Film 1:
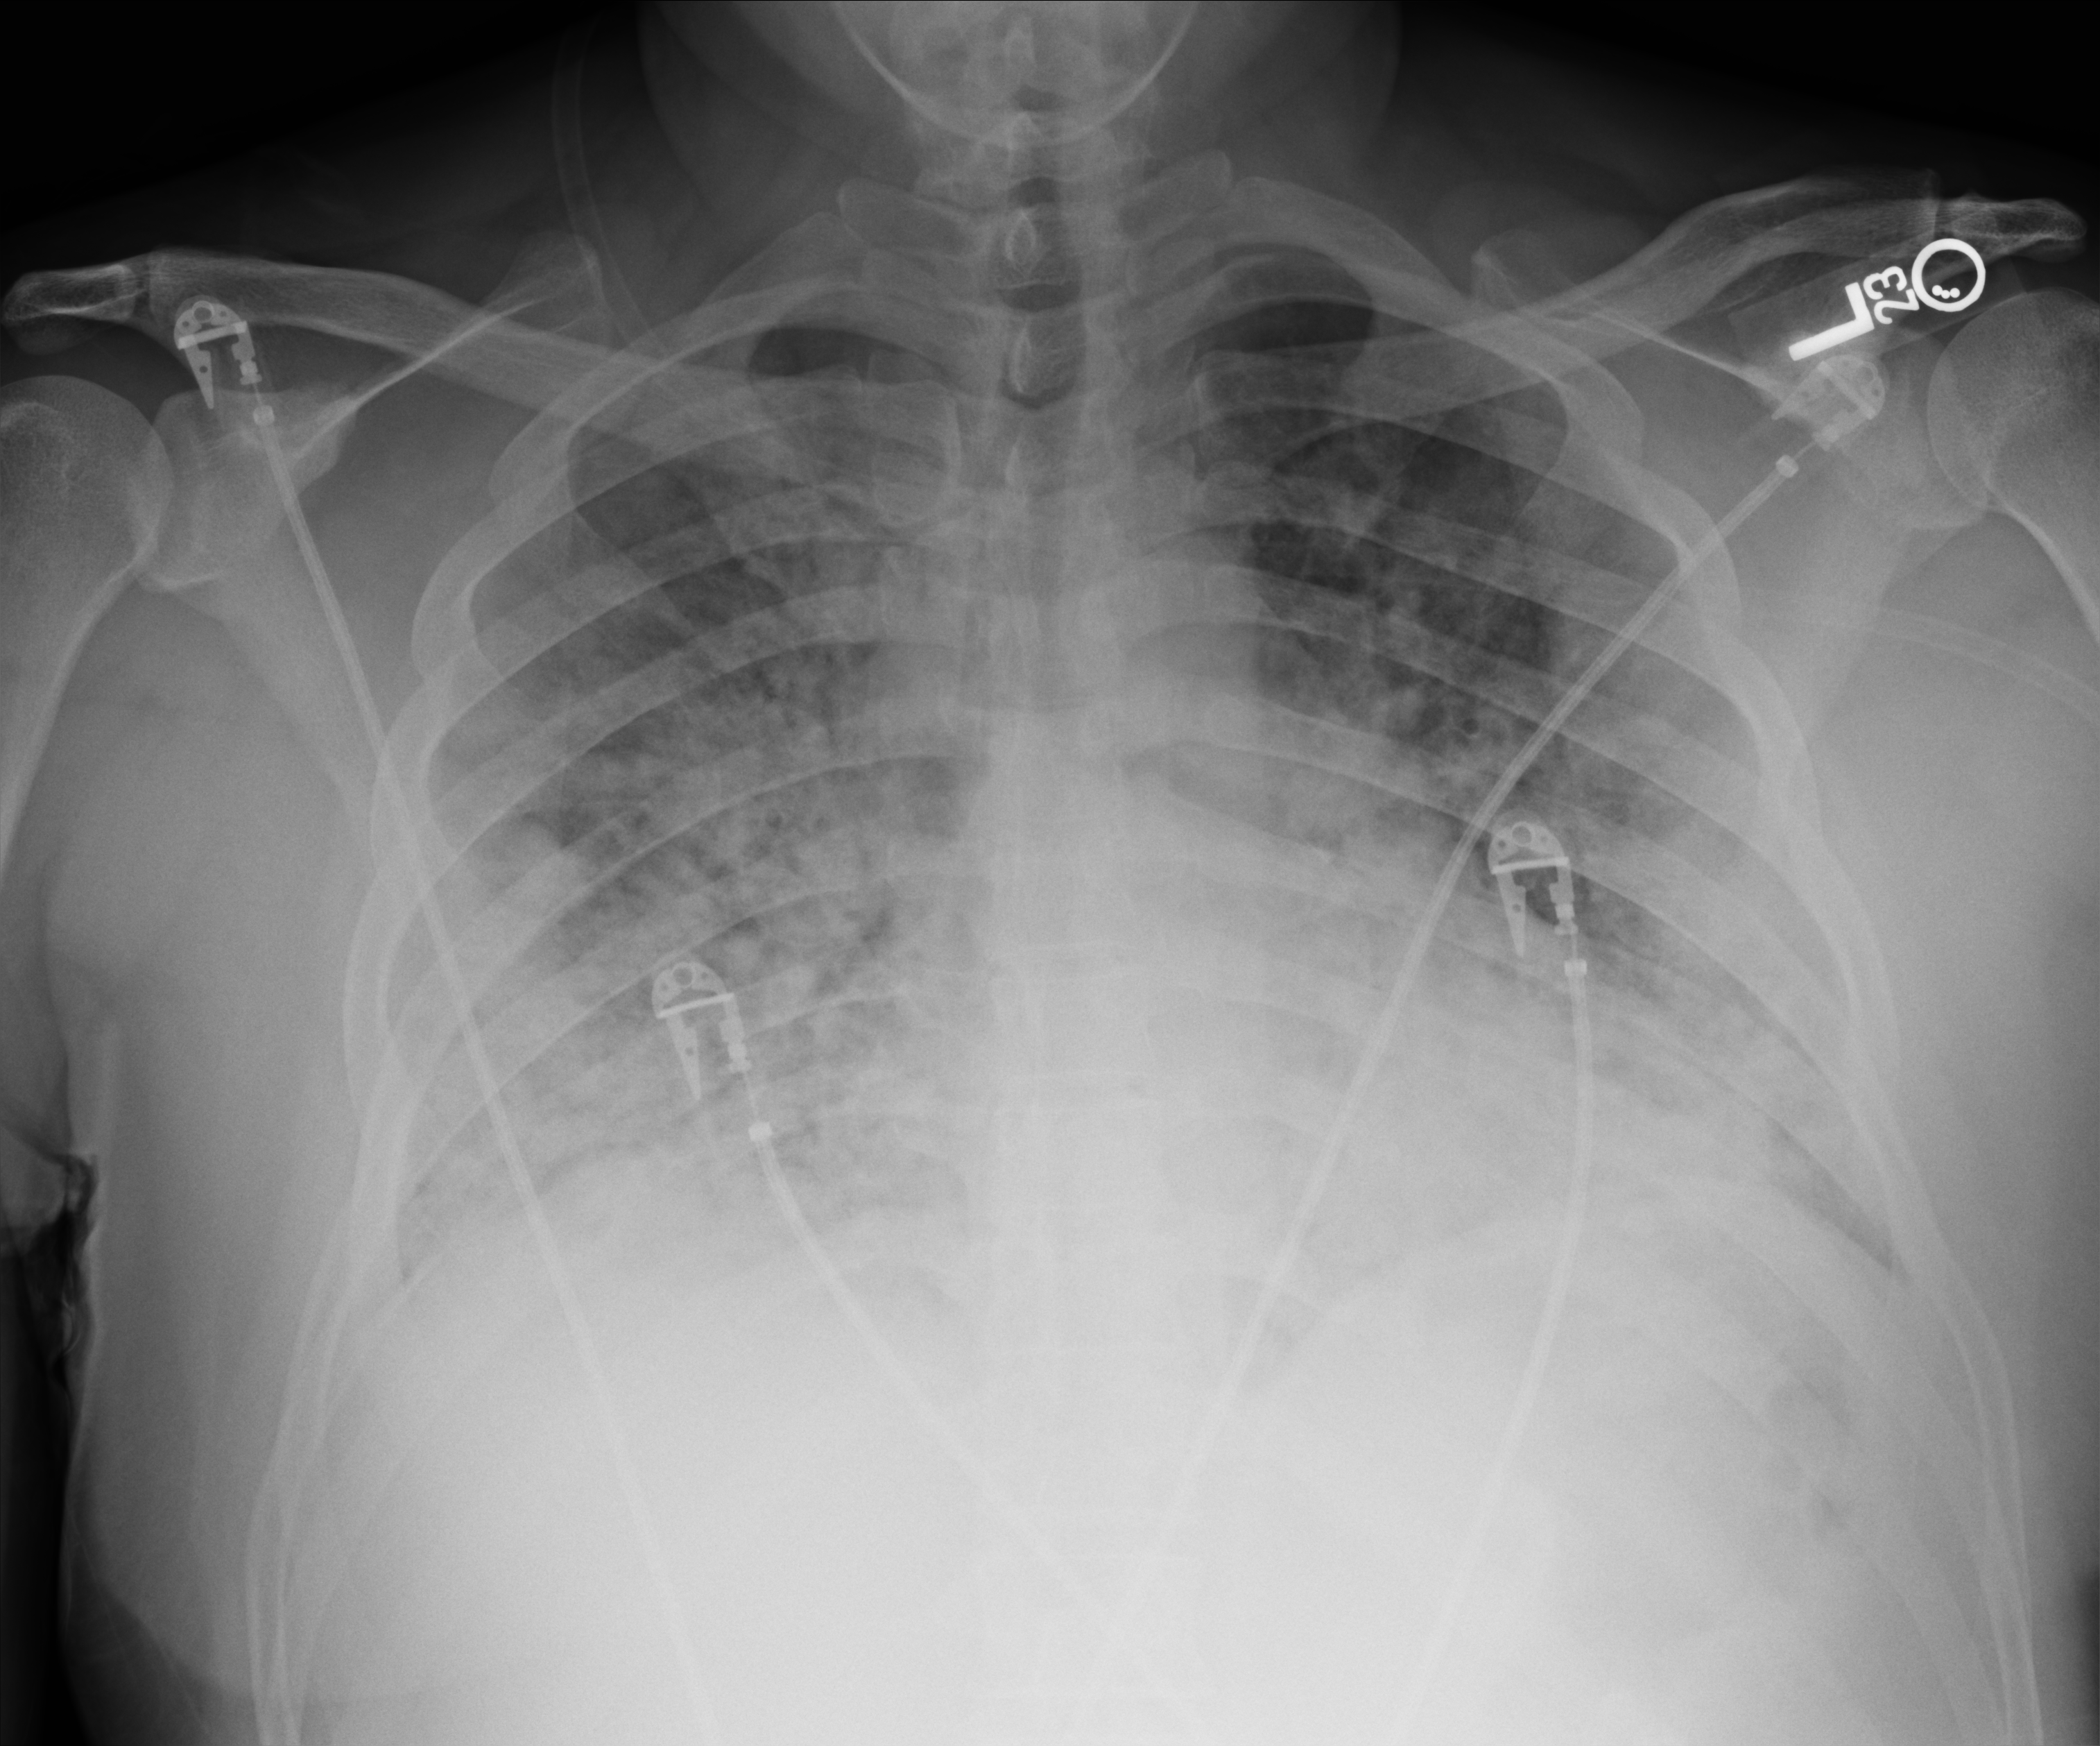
Chest X-ray, frontal view.
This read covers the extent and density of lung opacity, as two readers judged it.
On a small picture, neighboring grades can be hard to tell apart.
Right lung: mixed opacity, mostly consolidation, involving over 75%. Left lung: mixed opacity, mostly ground-glass, involving 51–100% (readers differ).
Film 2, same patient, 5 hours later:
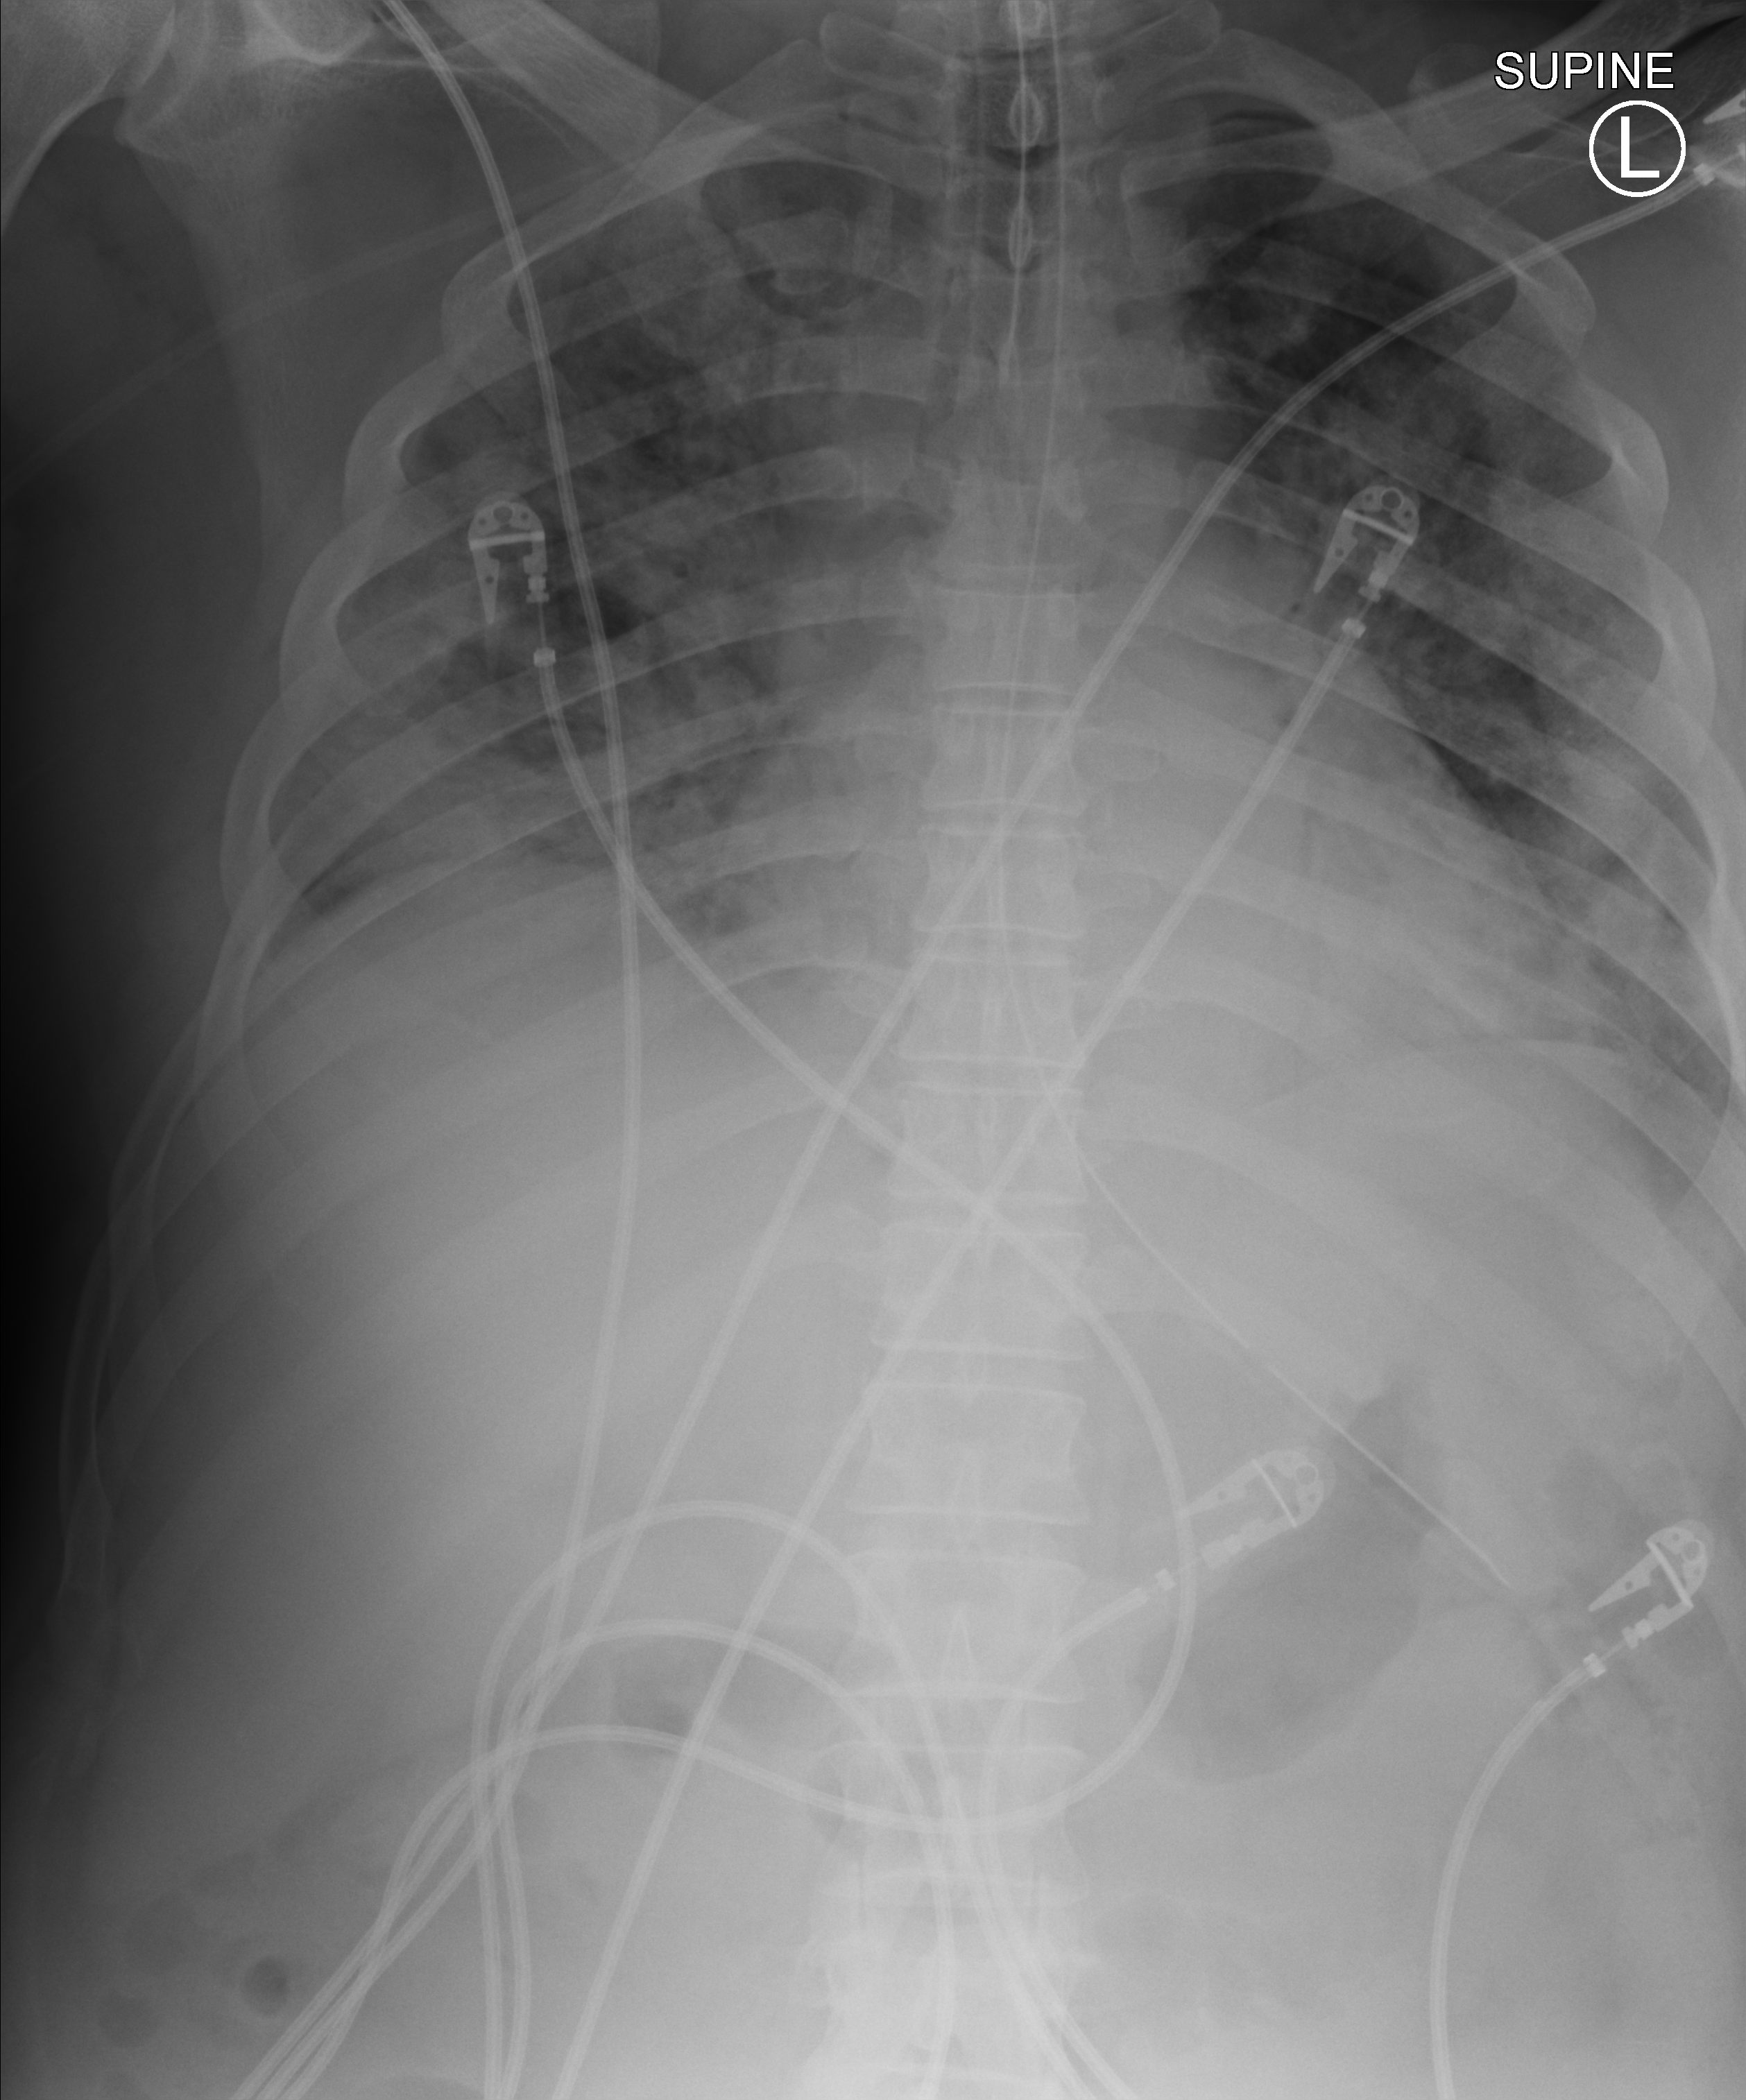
Right lung: mixed opacity, mostly consolidation, involving over 75%. Left lung: mixed opacity, mostly ground-glass, involving over 75%.
Note: nasogastric tube present.
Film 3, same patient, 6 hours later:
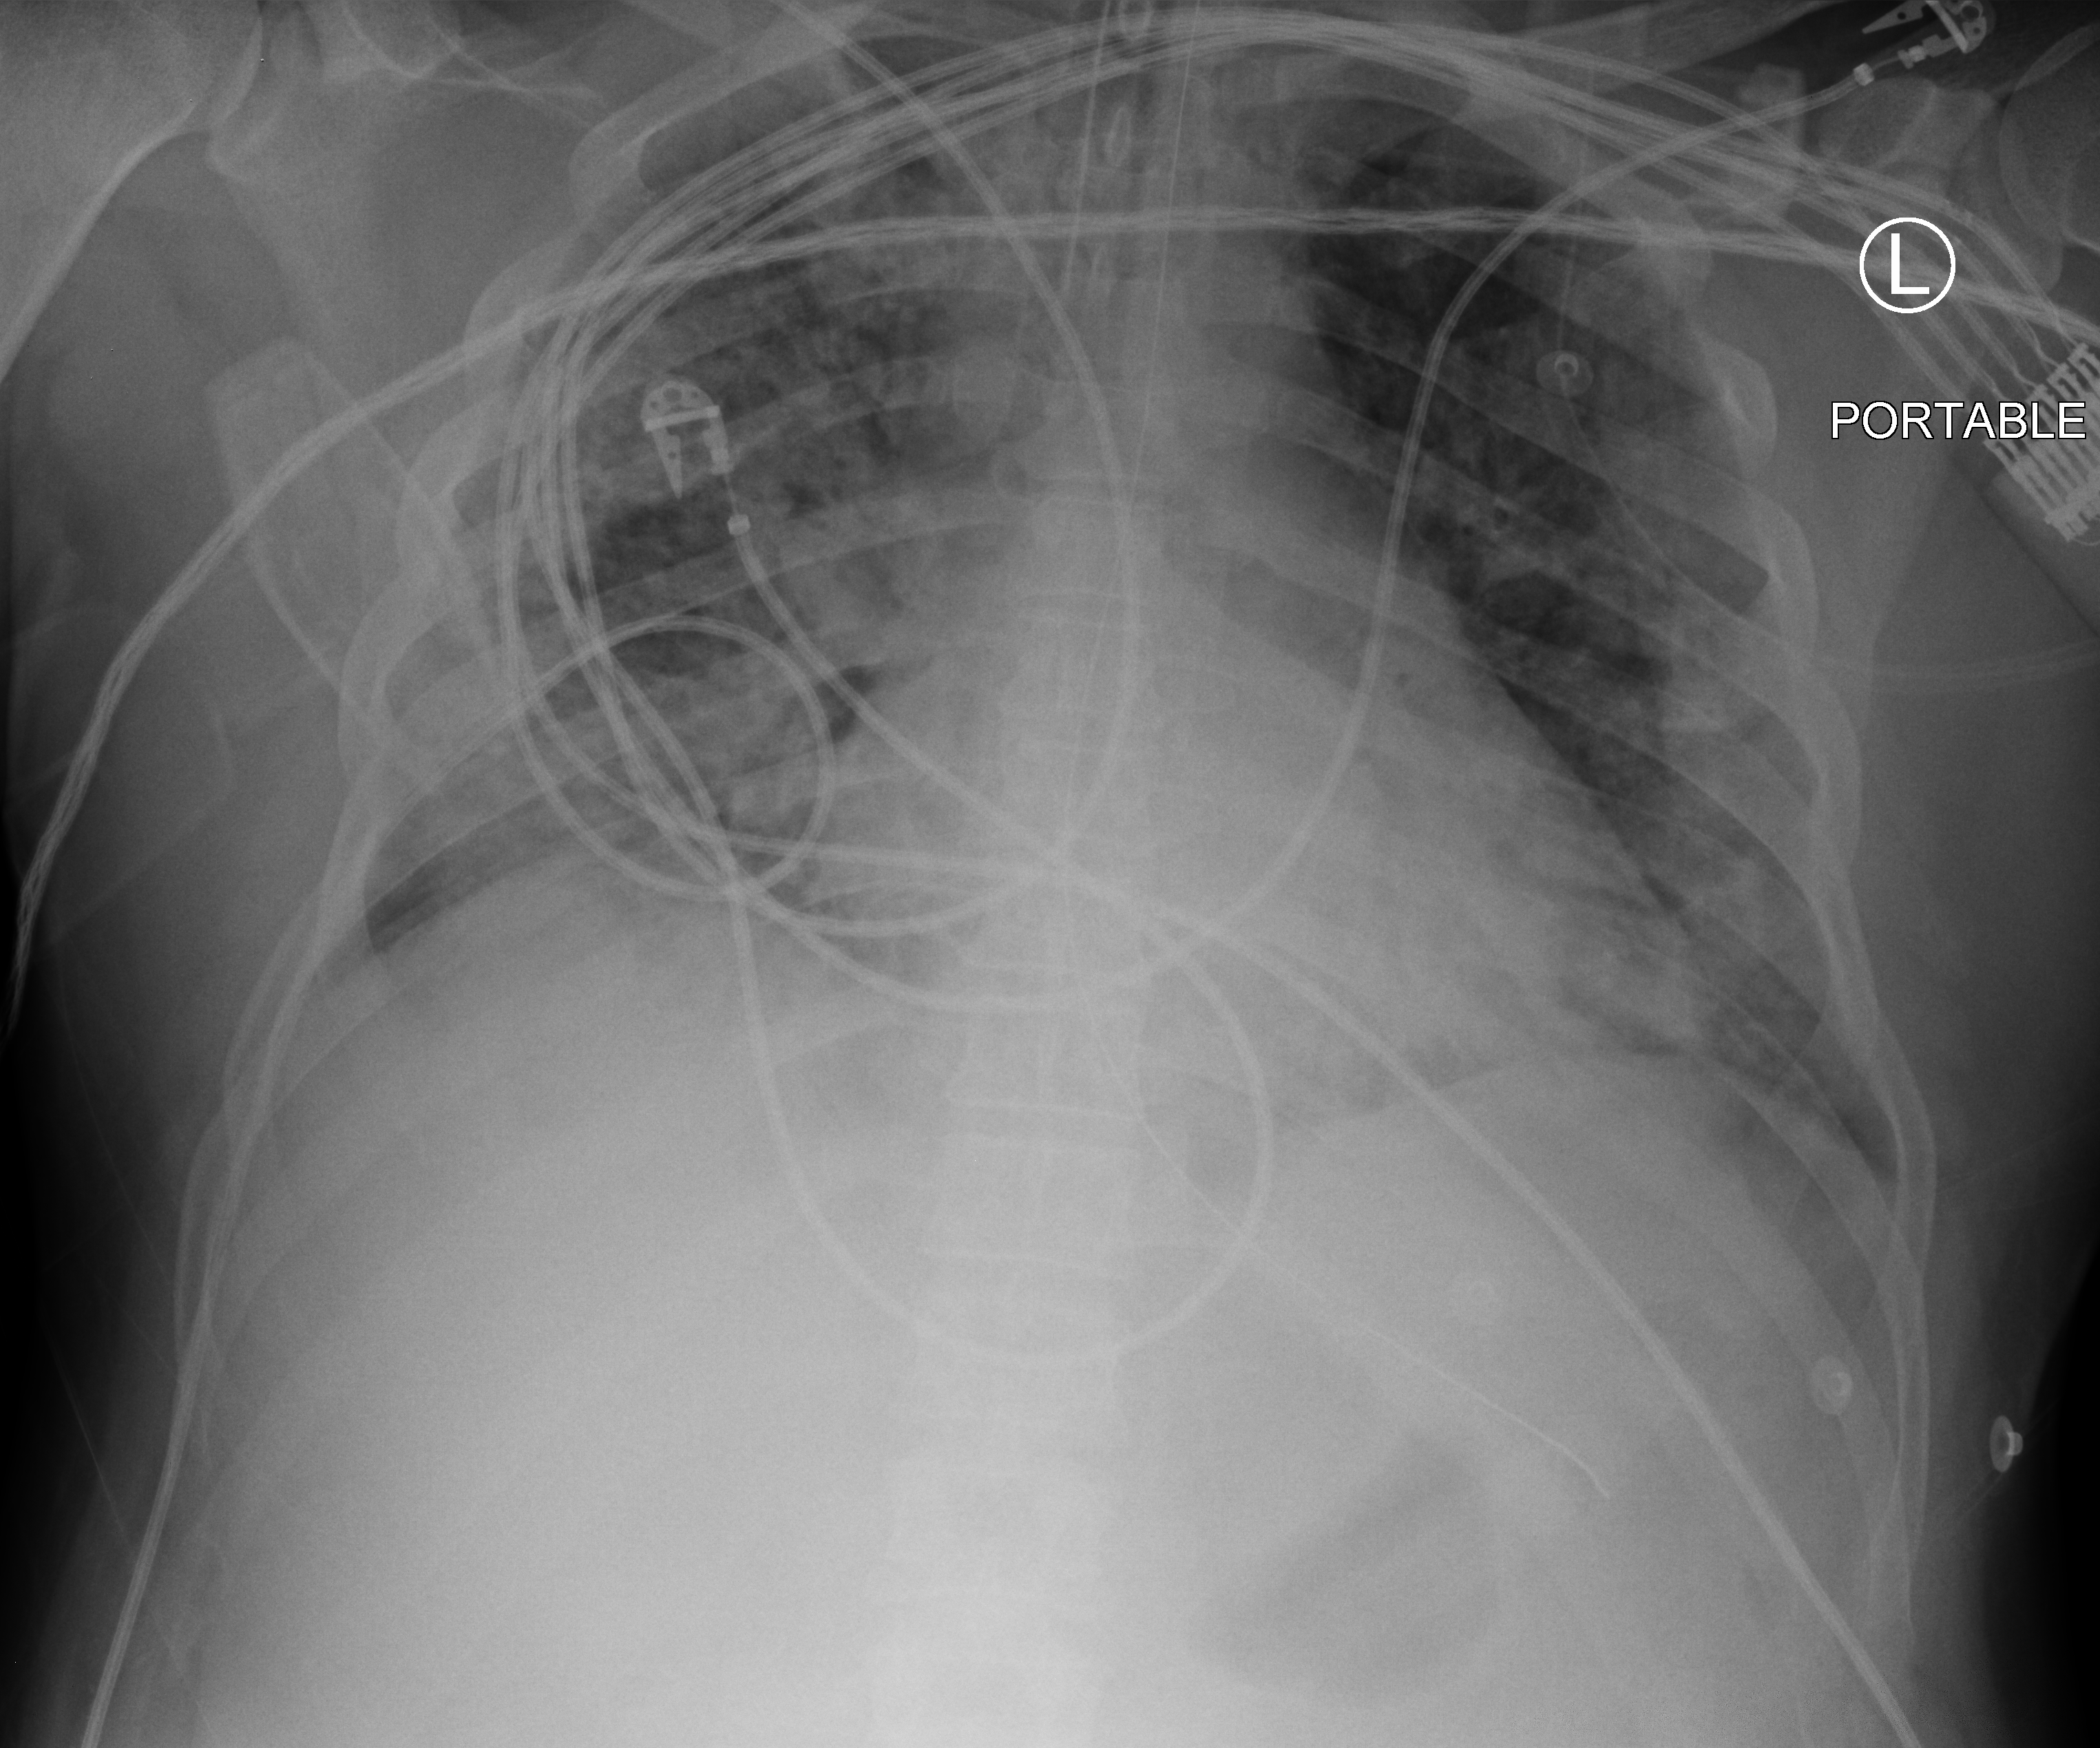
Right lung: mixed opacity, mostly consolidation, involving over 75%. Left lung: mixed opacity, mostly ground-glass, involving over 75%.
From the first film to the last, mean total extent rose from 7.5 to 8 of 8.